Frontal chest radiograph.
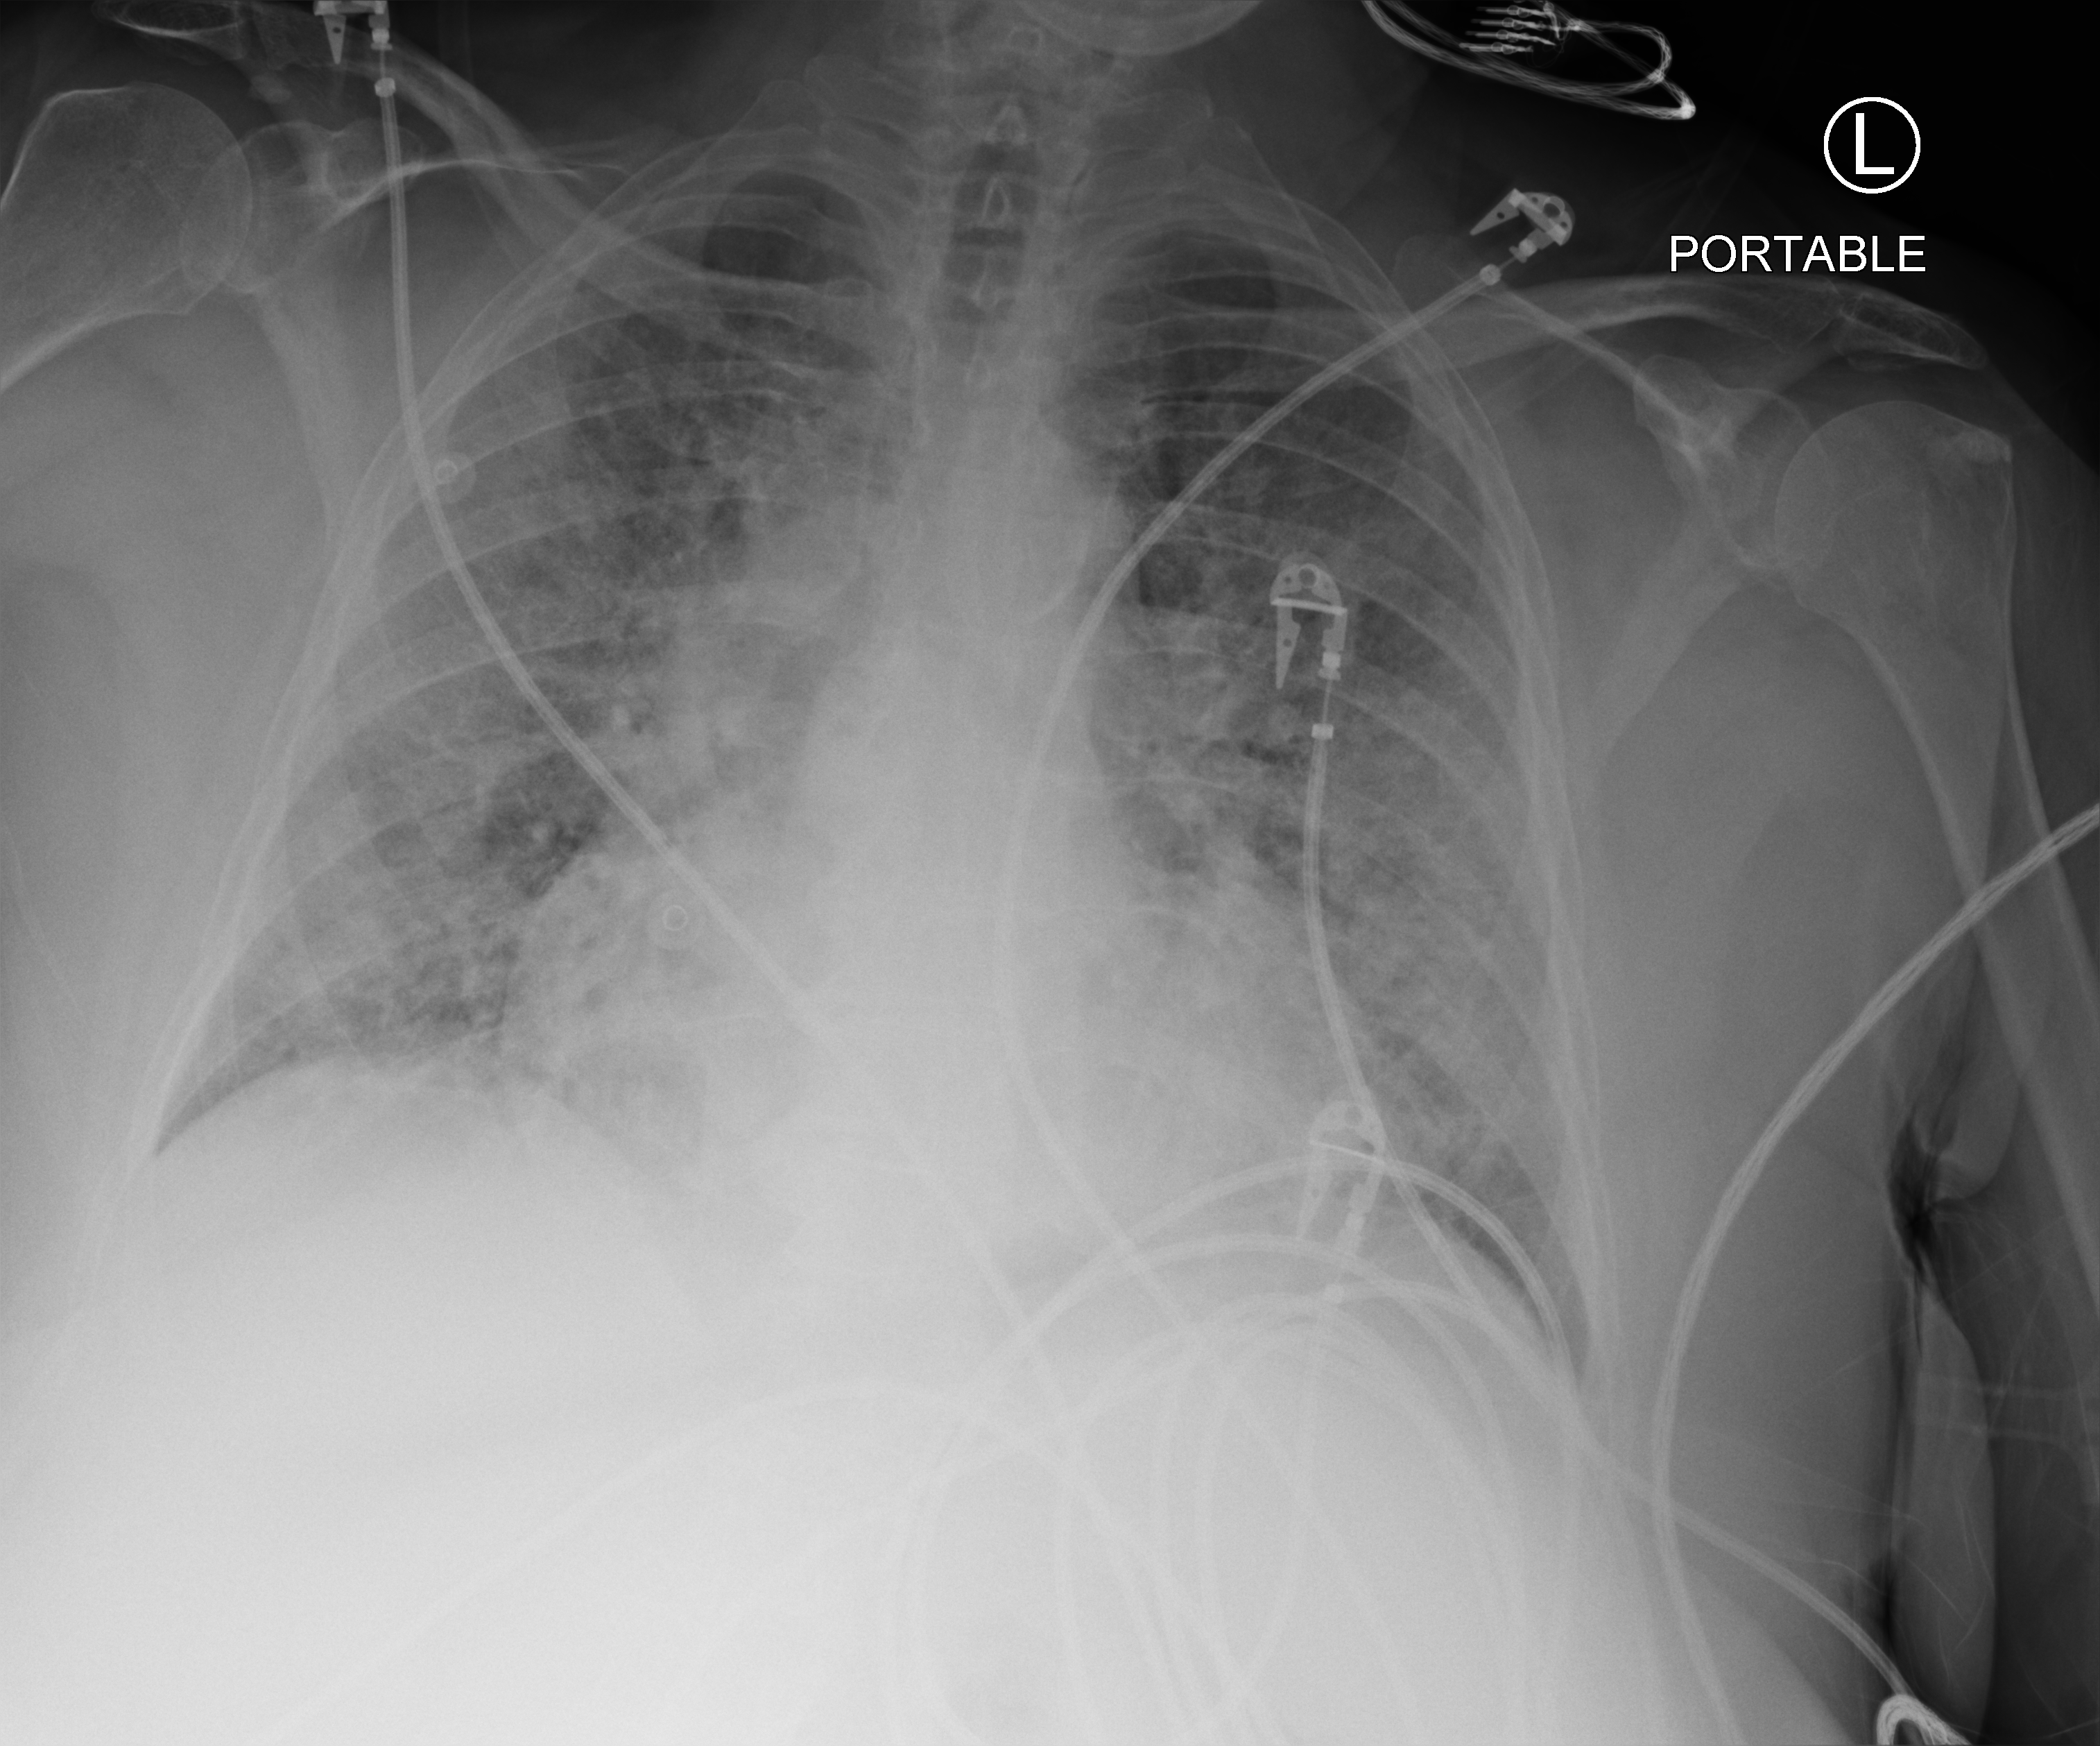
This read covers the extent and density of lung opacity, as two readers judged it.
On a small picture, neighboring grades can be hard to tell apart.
Right lung: one reader saw ground-glass opacity, involving 51–75%; the other saw mixed opacity, mostly ground-glass, involving over 75%. Left lung: one reader saw ground-glass opacity, involving 51–75%; the other saw mixed opacity, mostly ground-glass, involving over 75%.